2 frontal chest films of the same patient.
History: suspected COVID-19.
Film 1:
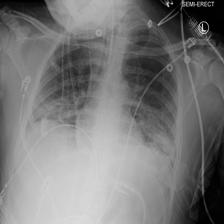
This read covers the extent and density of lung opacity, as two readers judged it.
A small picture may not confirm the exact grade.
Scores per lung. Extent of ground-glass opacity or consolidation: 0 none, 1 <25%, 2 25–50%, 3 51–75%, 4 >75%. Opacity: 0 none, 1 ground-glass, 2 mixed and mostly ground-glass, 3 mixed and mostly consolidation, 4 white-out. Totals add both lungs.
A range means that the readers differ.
Right lung extent 3, opacity 1–2; left lung extent 1–2, opacity 1–2. Mean totals: extent 4.5 of 8, opacity 3 of 8.
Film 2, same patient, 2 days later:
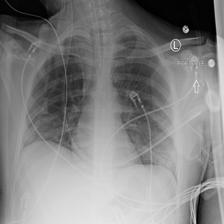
Right lung extent 1–2, opacity 1; left lung extent 1–2, opacity 1. Mean totals: extent 3 of 8, opacity 2 of 8.
From the first film to the last, mean total extent fell from 4.5 to 3 of 8.